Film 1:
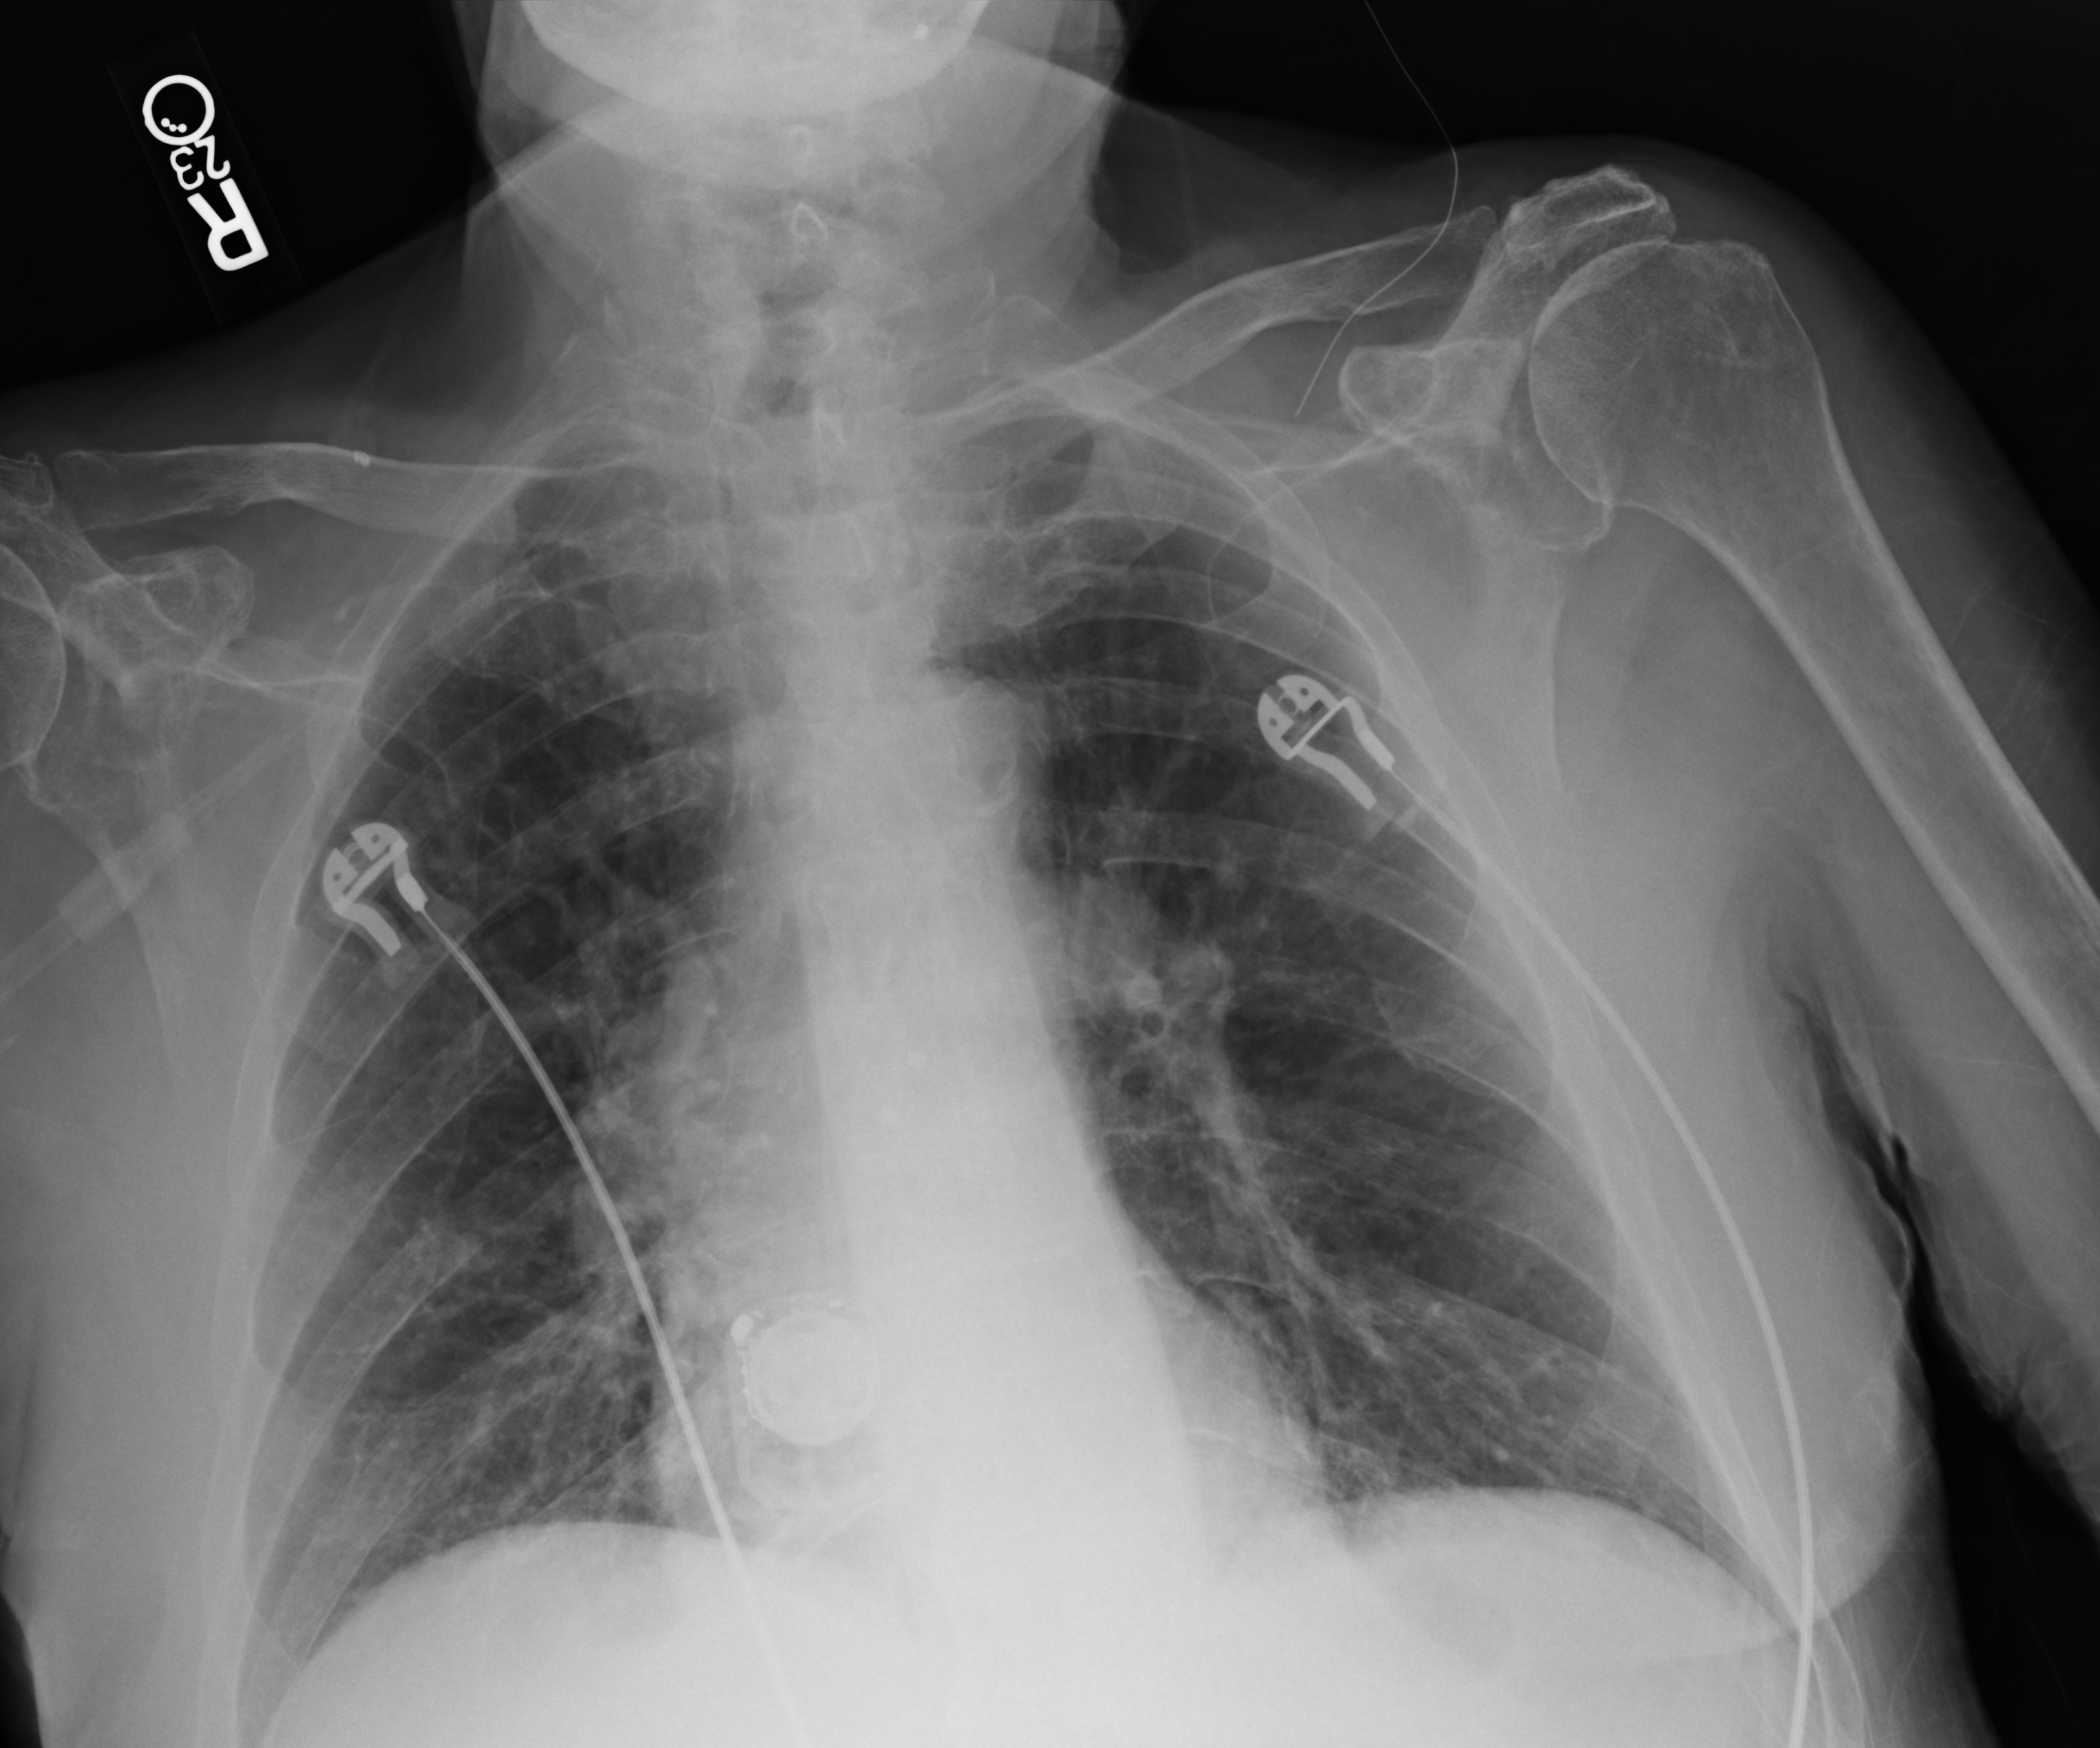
Frontal chest radiograph.
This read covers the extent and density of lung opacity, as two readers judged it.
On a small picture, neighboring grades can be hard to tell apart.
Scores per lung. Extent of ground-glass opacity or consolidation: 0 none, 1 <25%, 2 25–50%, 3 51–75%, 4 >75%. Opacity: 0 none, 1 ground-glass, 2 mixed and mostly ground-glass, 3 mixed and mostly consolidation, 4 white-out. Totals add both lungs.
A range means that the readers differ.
Right lung extent 0, opacity 0; left lung extent 0, opacity 0. Mean totals: extent 0 of 8, opacity 0 of 8.
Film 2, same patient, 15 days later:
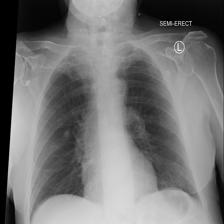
Right lung extent 0, opacity 0; left lung extent 0–1, opacity 0–1. Mean totals: extent 0.5 of 8, opacity 0.5 of 8.
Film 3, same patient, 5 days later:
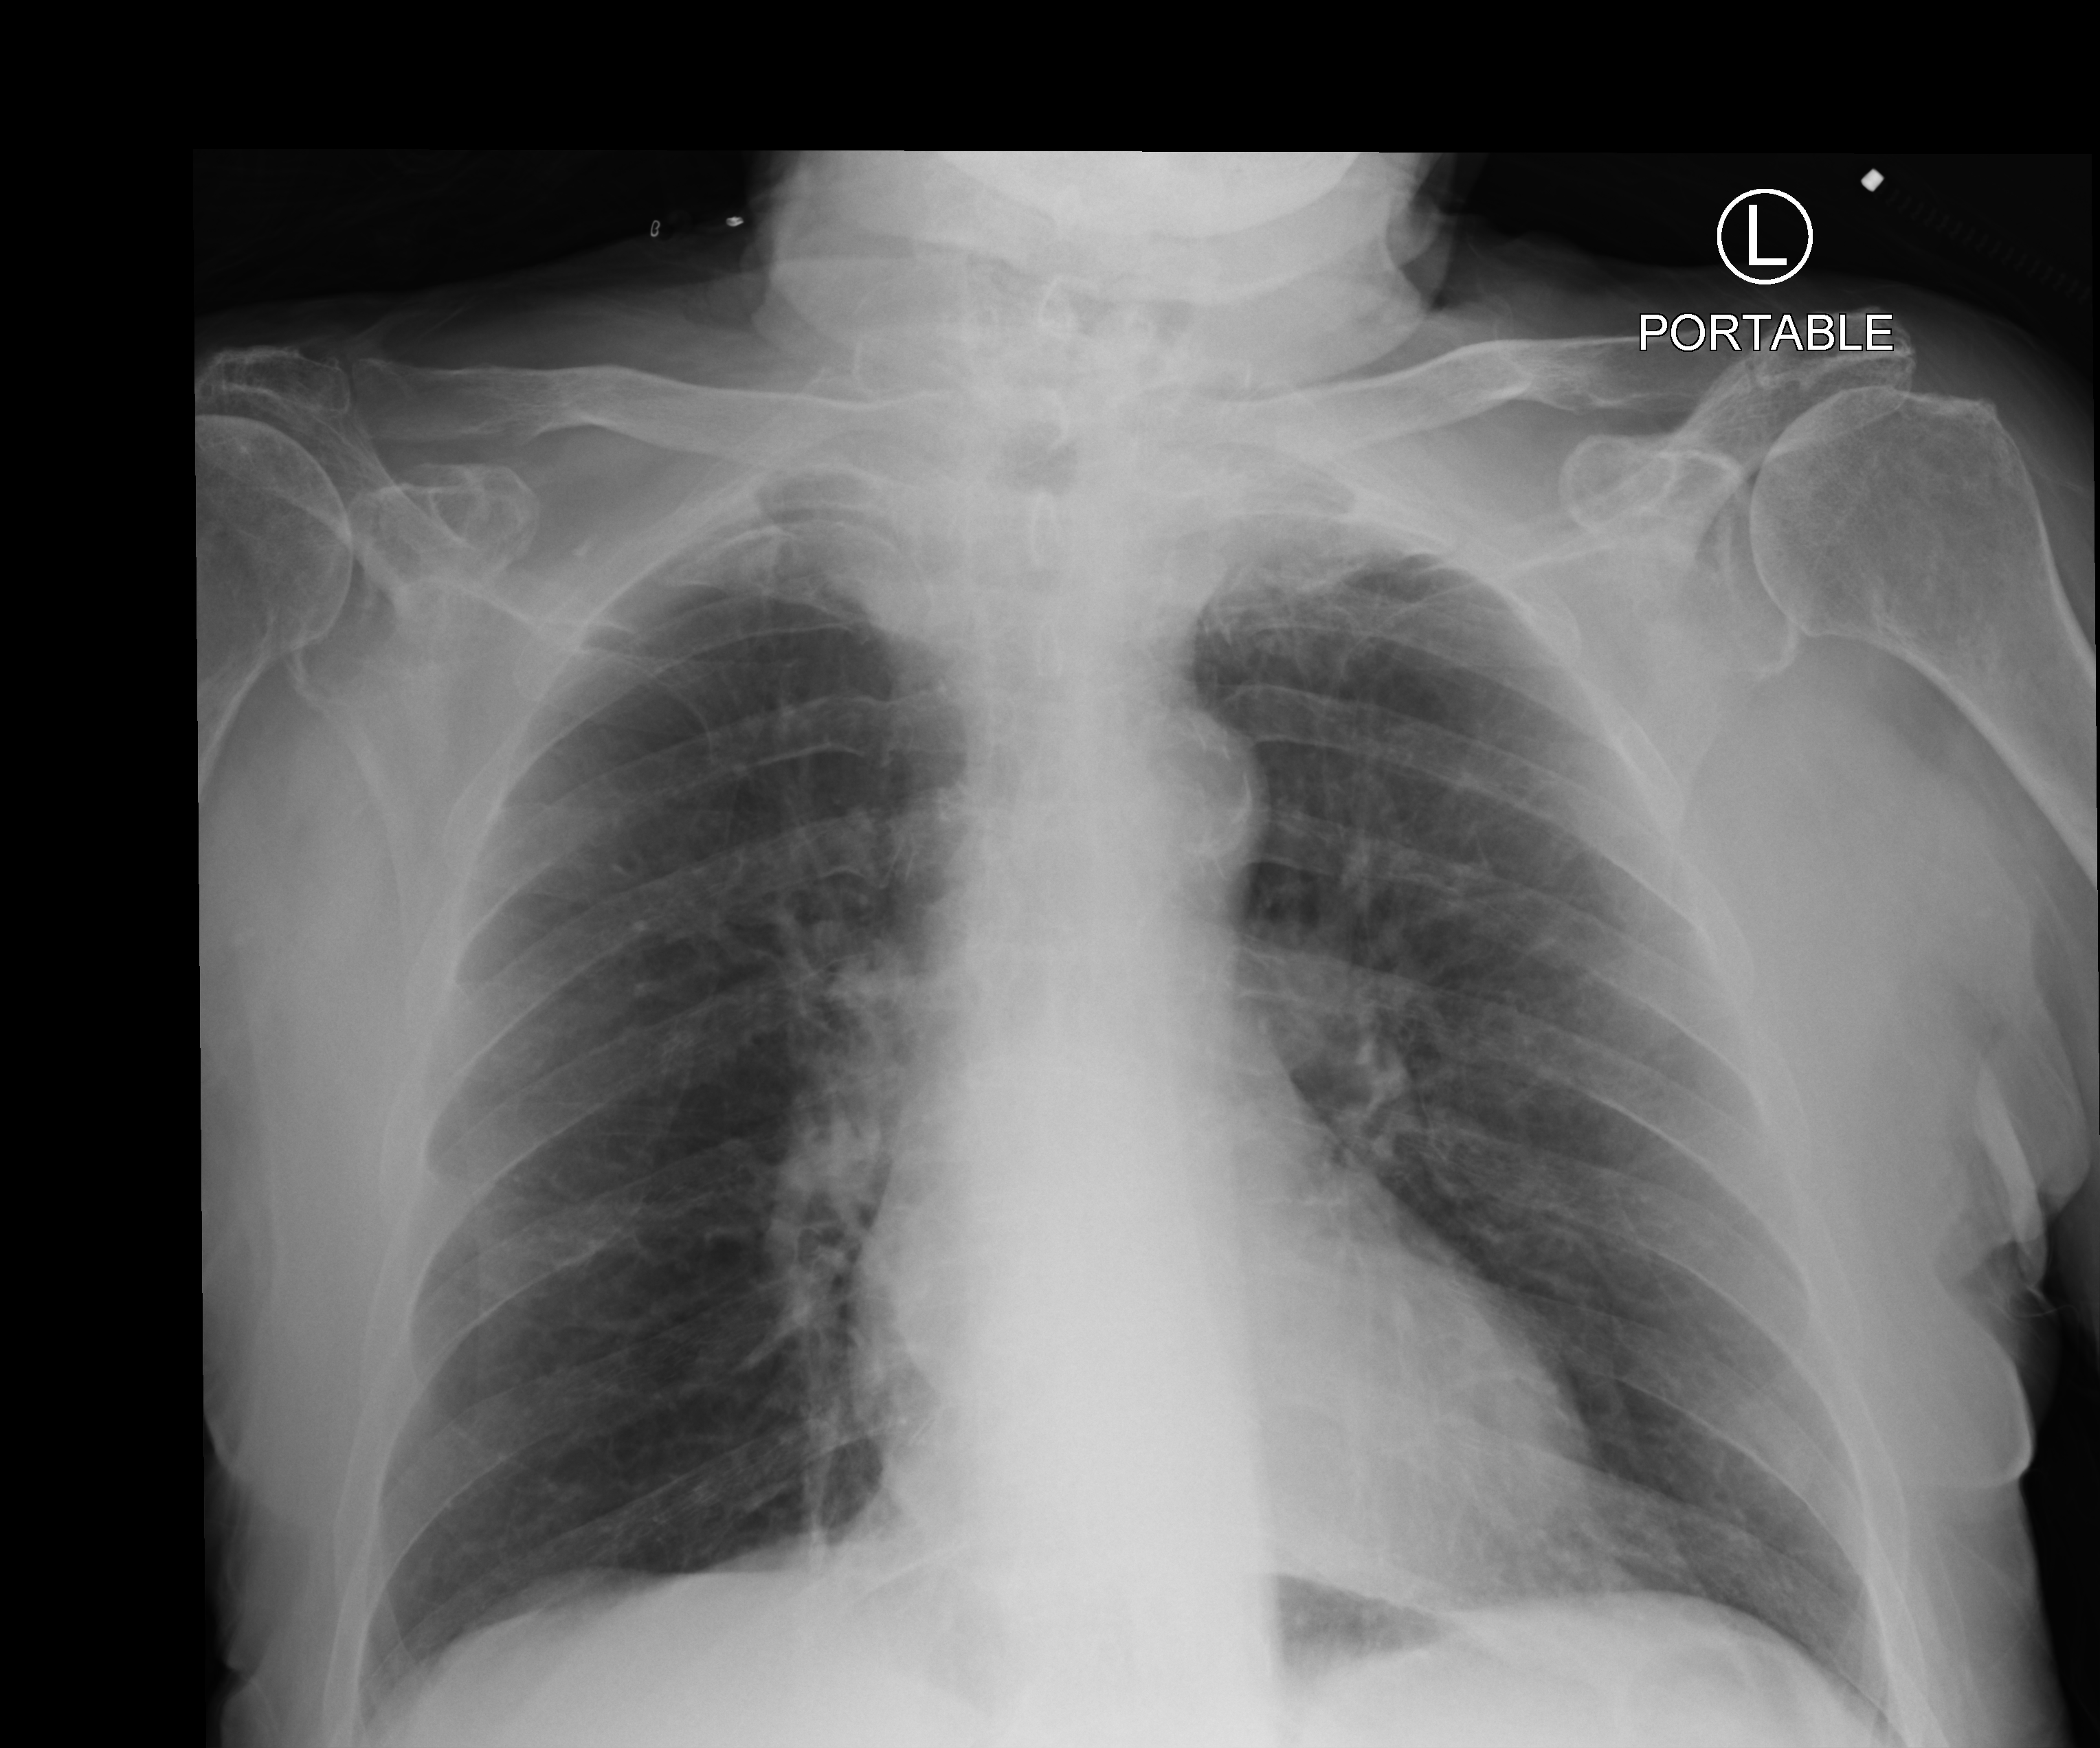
Right lung extent 0, opacity 0; left lung extent 0–1, opacity 0–1. Mean totals: extent 0.5 of 8, opacity 0.5 of 8.
Mean total extent rose from 0 of 8 on the first film to 0.5 on the last.